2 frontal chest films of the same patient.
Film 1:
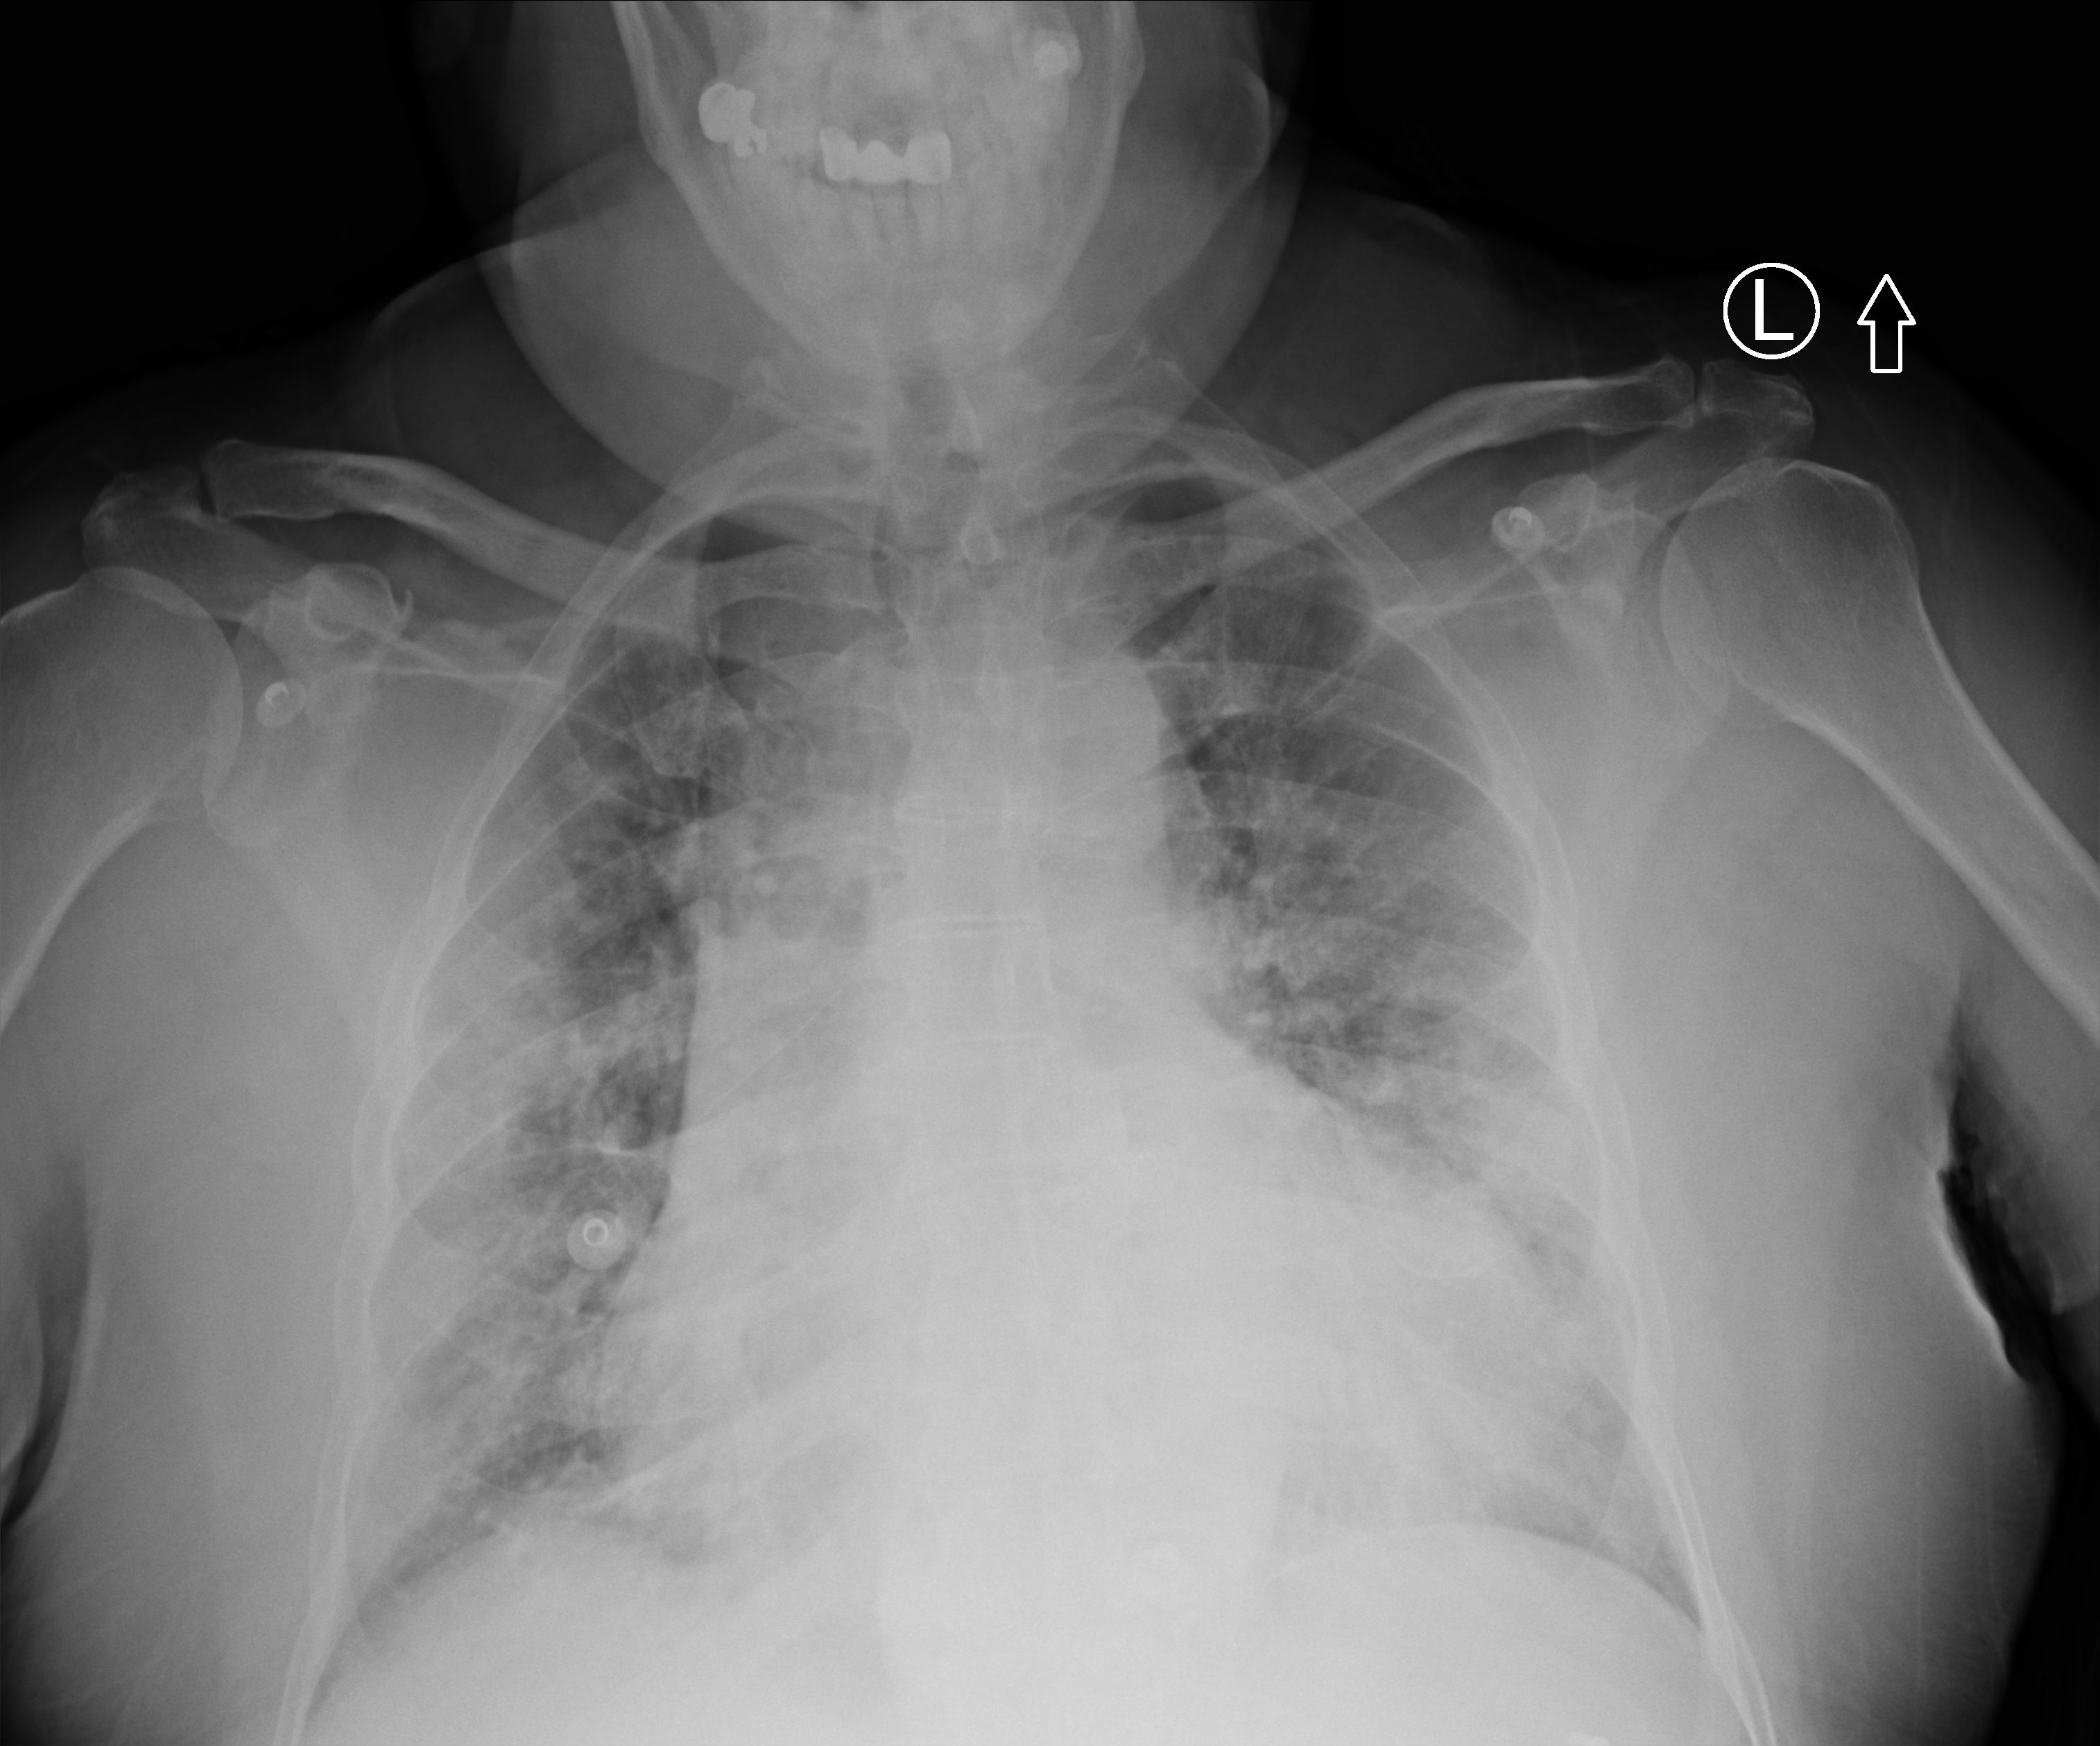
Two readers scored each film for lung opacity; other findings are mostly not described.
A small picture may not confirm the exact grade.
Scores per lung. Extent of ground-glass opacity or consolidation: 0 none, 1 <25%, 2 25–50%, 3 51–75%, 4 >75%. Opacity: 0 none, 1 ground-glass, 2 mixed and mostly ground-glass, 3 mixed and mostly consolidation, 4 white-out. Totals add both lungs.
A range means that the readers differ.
Right lung extent 3, opacity 1; left lung extent 2–3, opacity 1. Mean totals: extent 5.5 of 8, opacity 2 of 8.
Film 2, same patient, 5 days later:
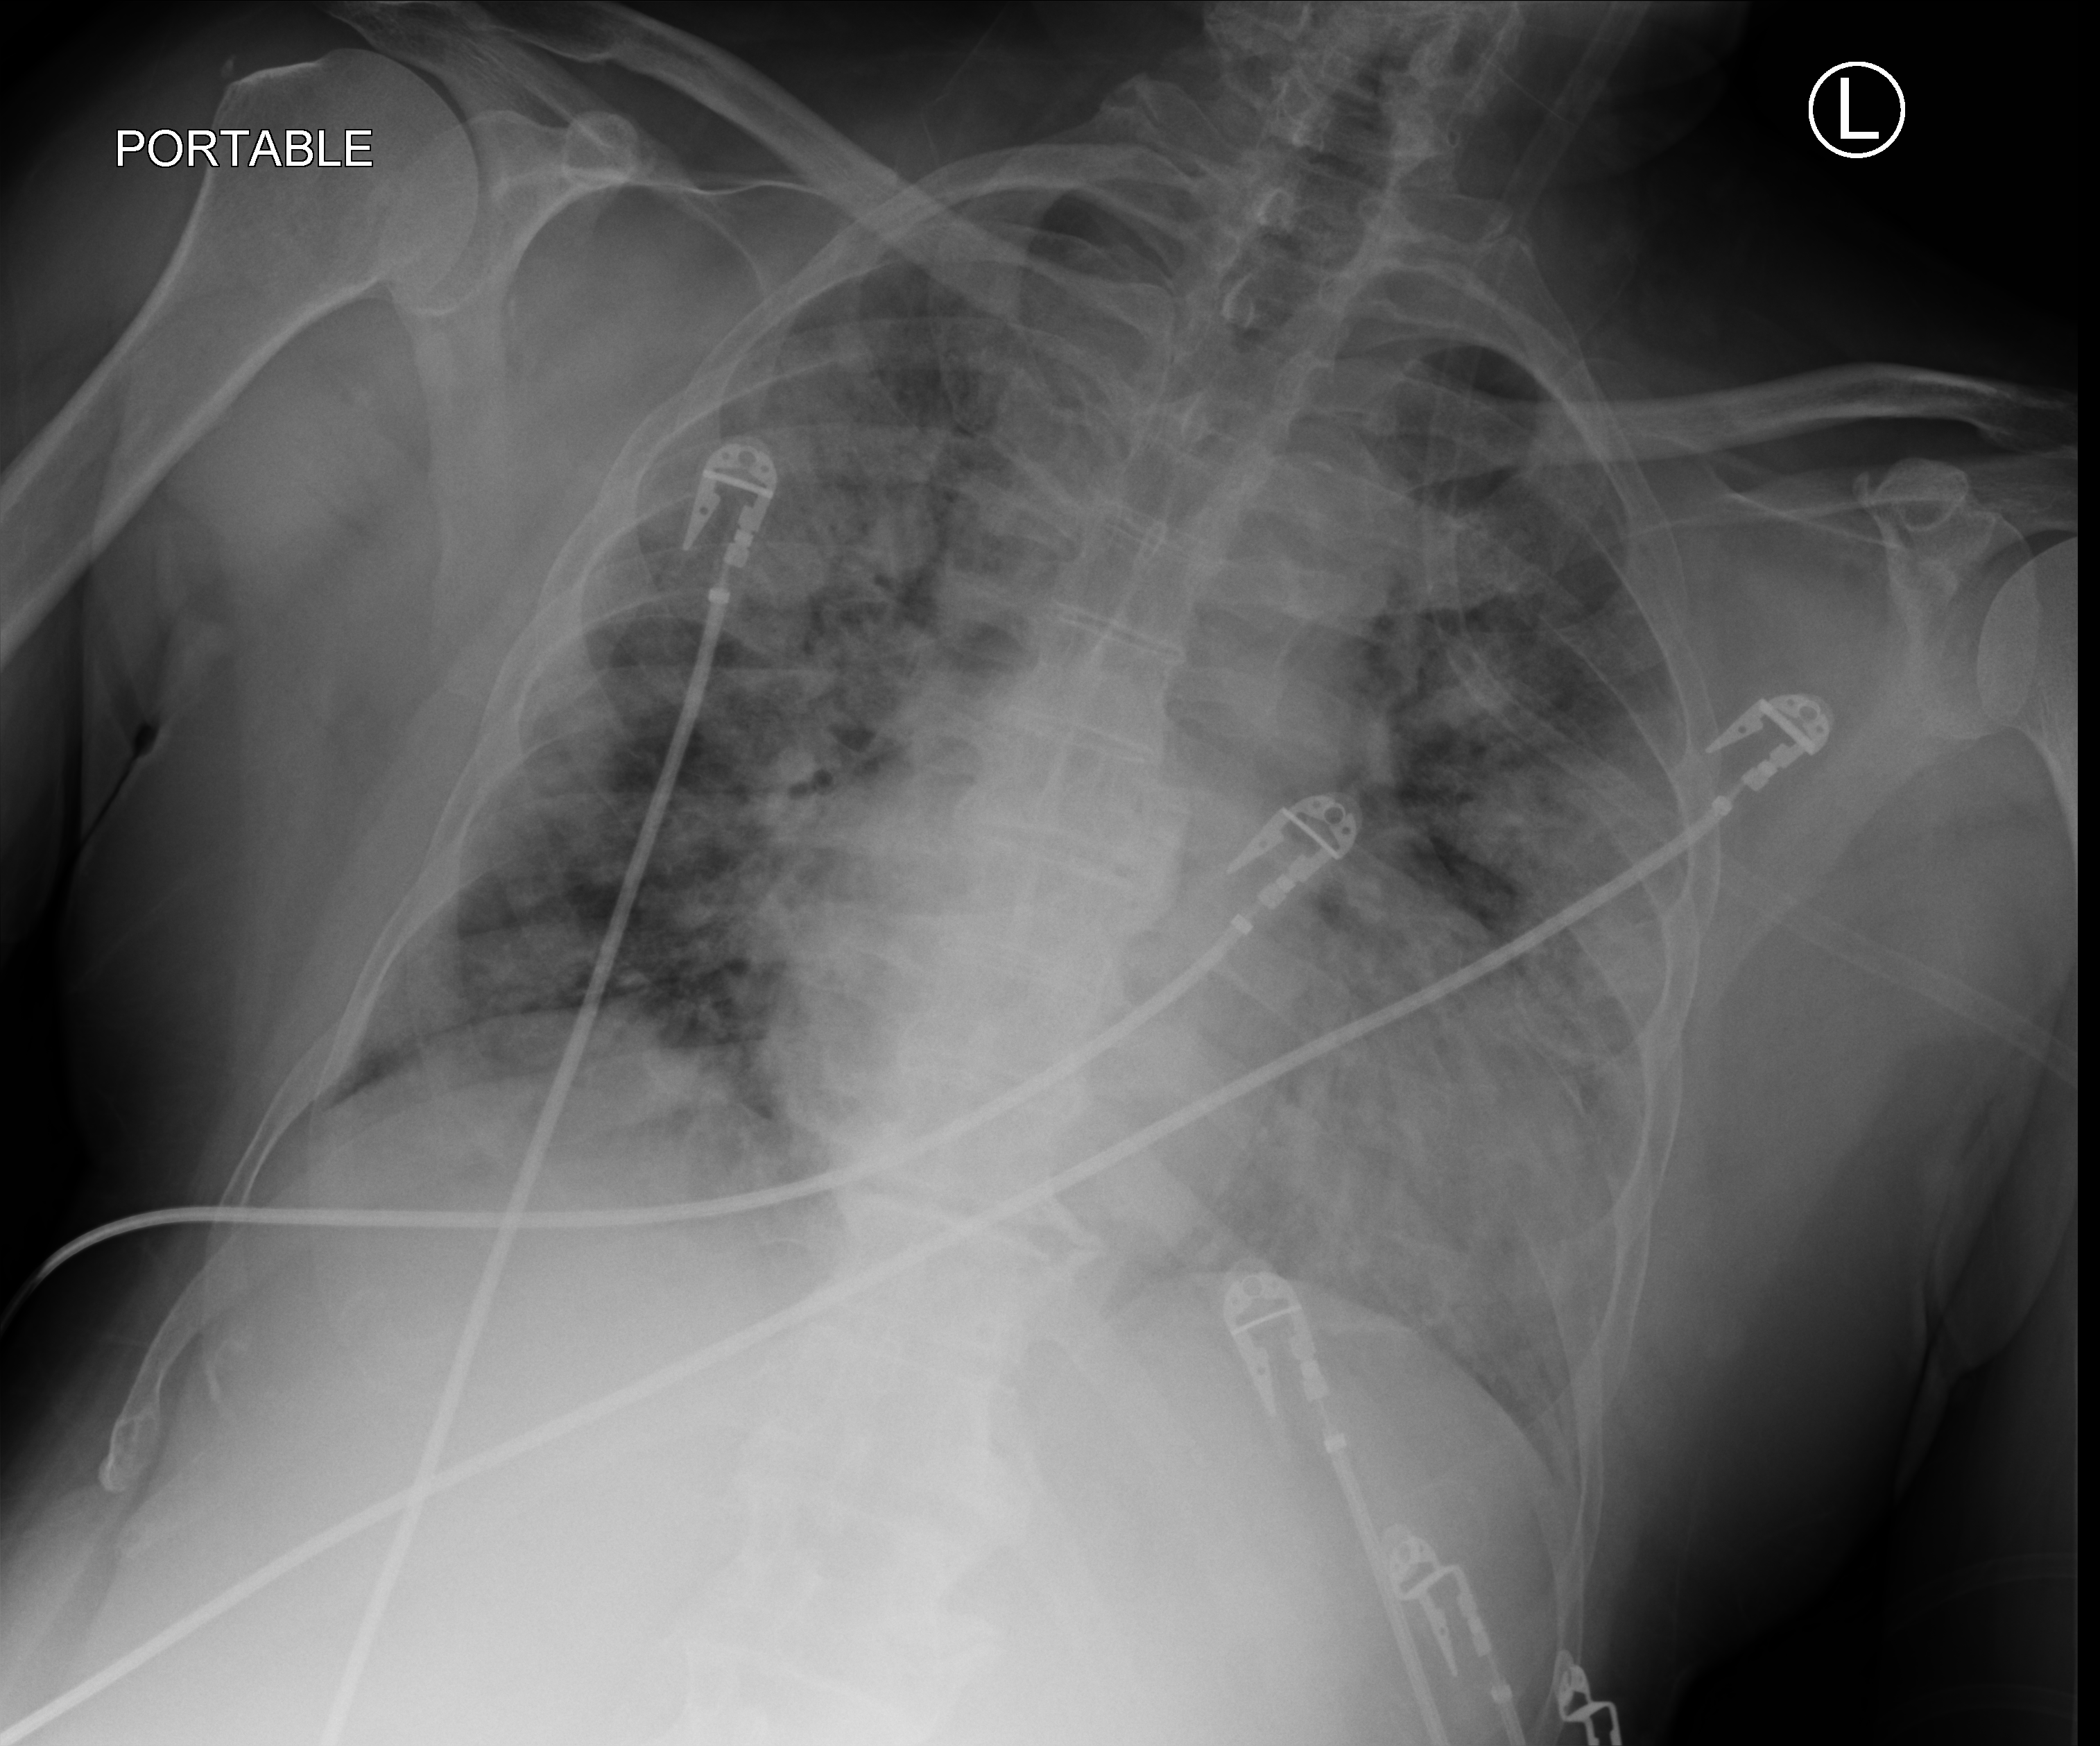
Right lung extent 4, opacity 2; left lung extent 4, opacity 2. Mean totals: extent 8 of 8, opacity 4 of 8.
Mean total extent rose from 5.5 of 8 on the first film to 8 on the last.